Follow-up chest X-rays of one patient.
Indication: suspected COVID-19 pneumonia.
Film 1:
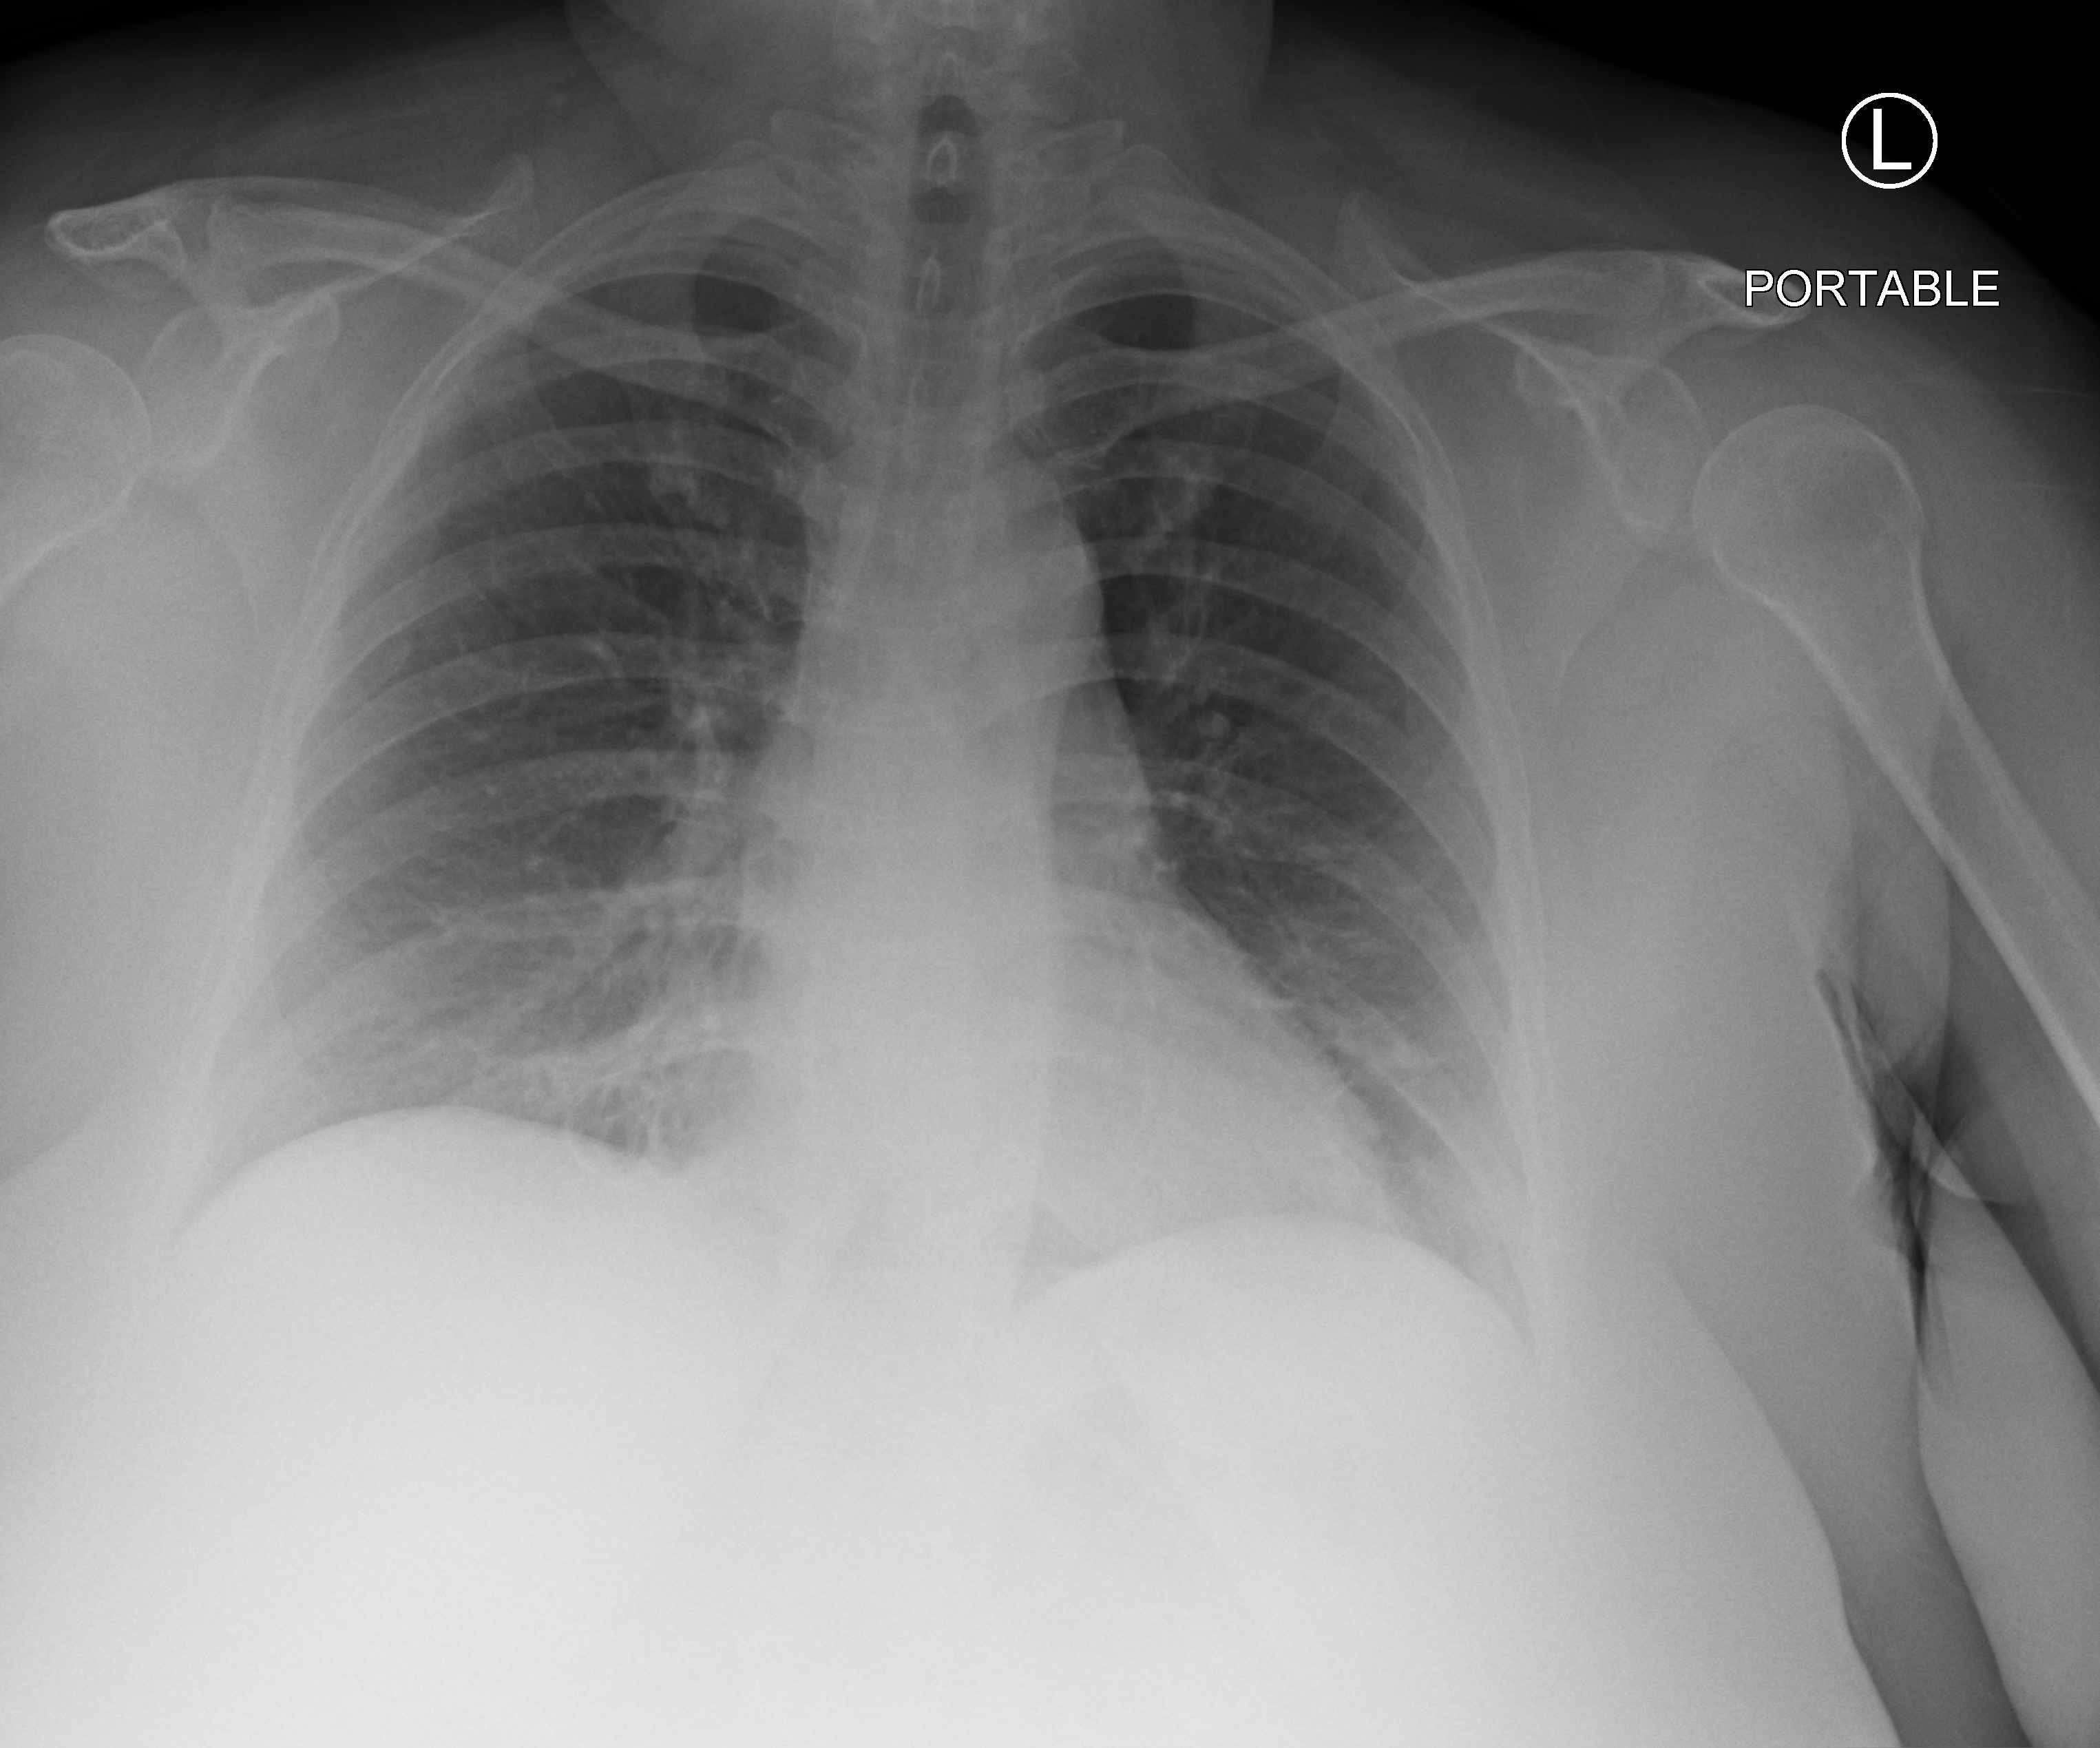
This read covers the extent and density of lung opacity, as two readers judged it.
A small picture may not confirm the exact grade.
Right lung: clear to one reader; ground-glass opacity involving under 25% to the other. Left lung: one reader saw ground-glass opacity, involving under 25%; the other saw mixed opacity, mostly ground-glass, involving under 25%.
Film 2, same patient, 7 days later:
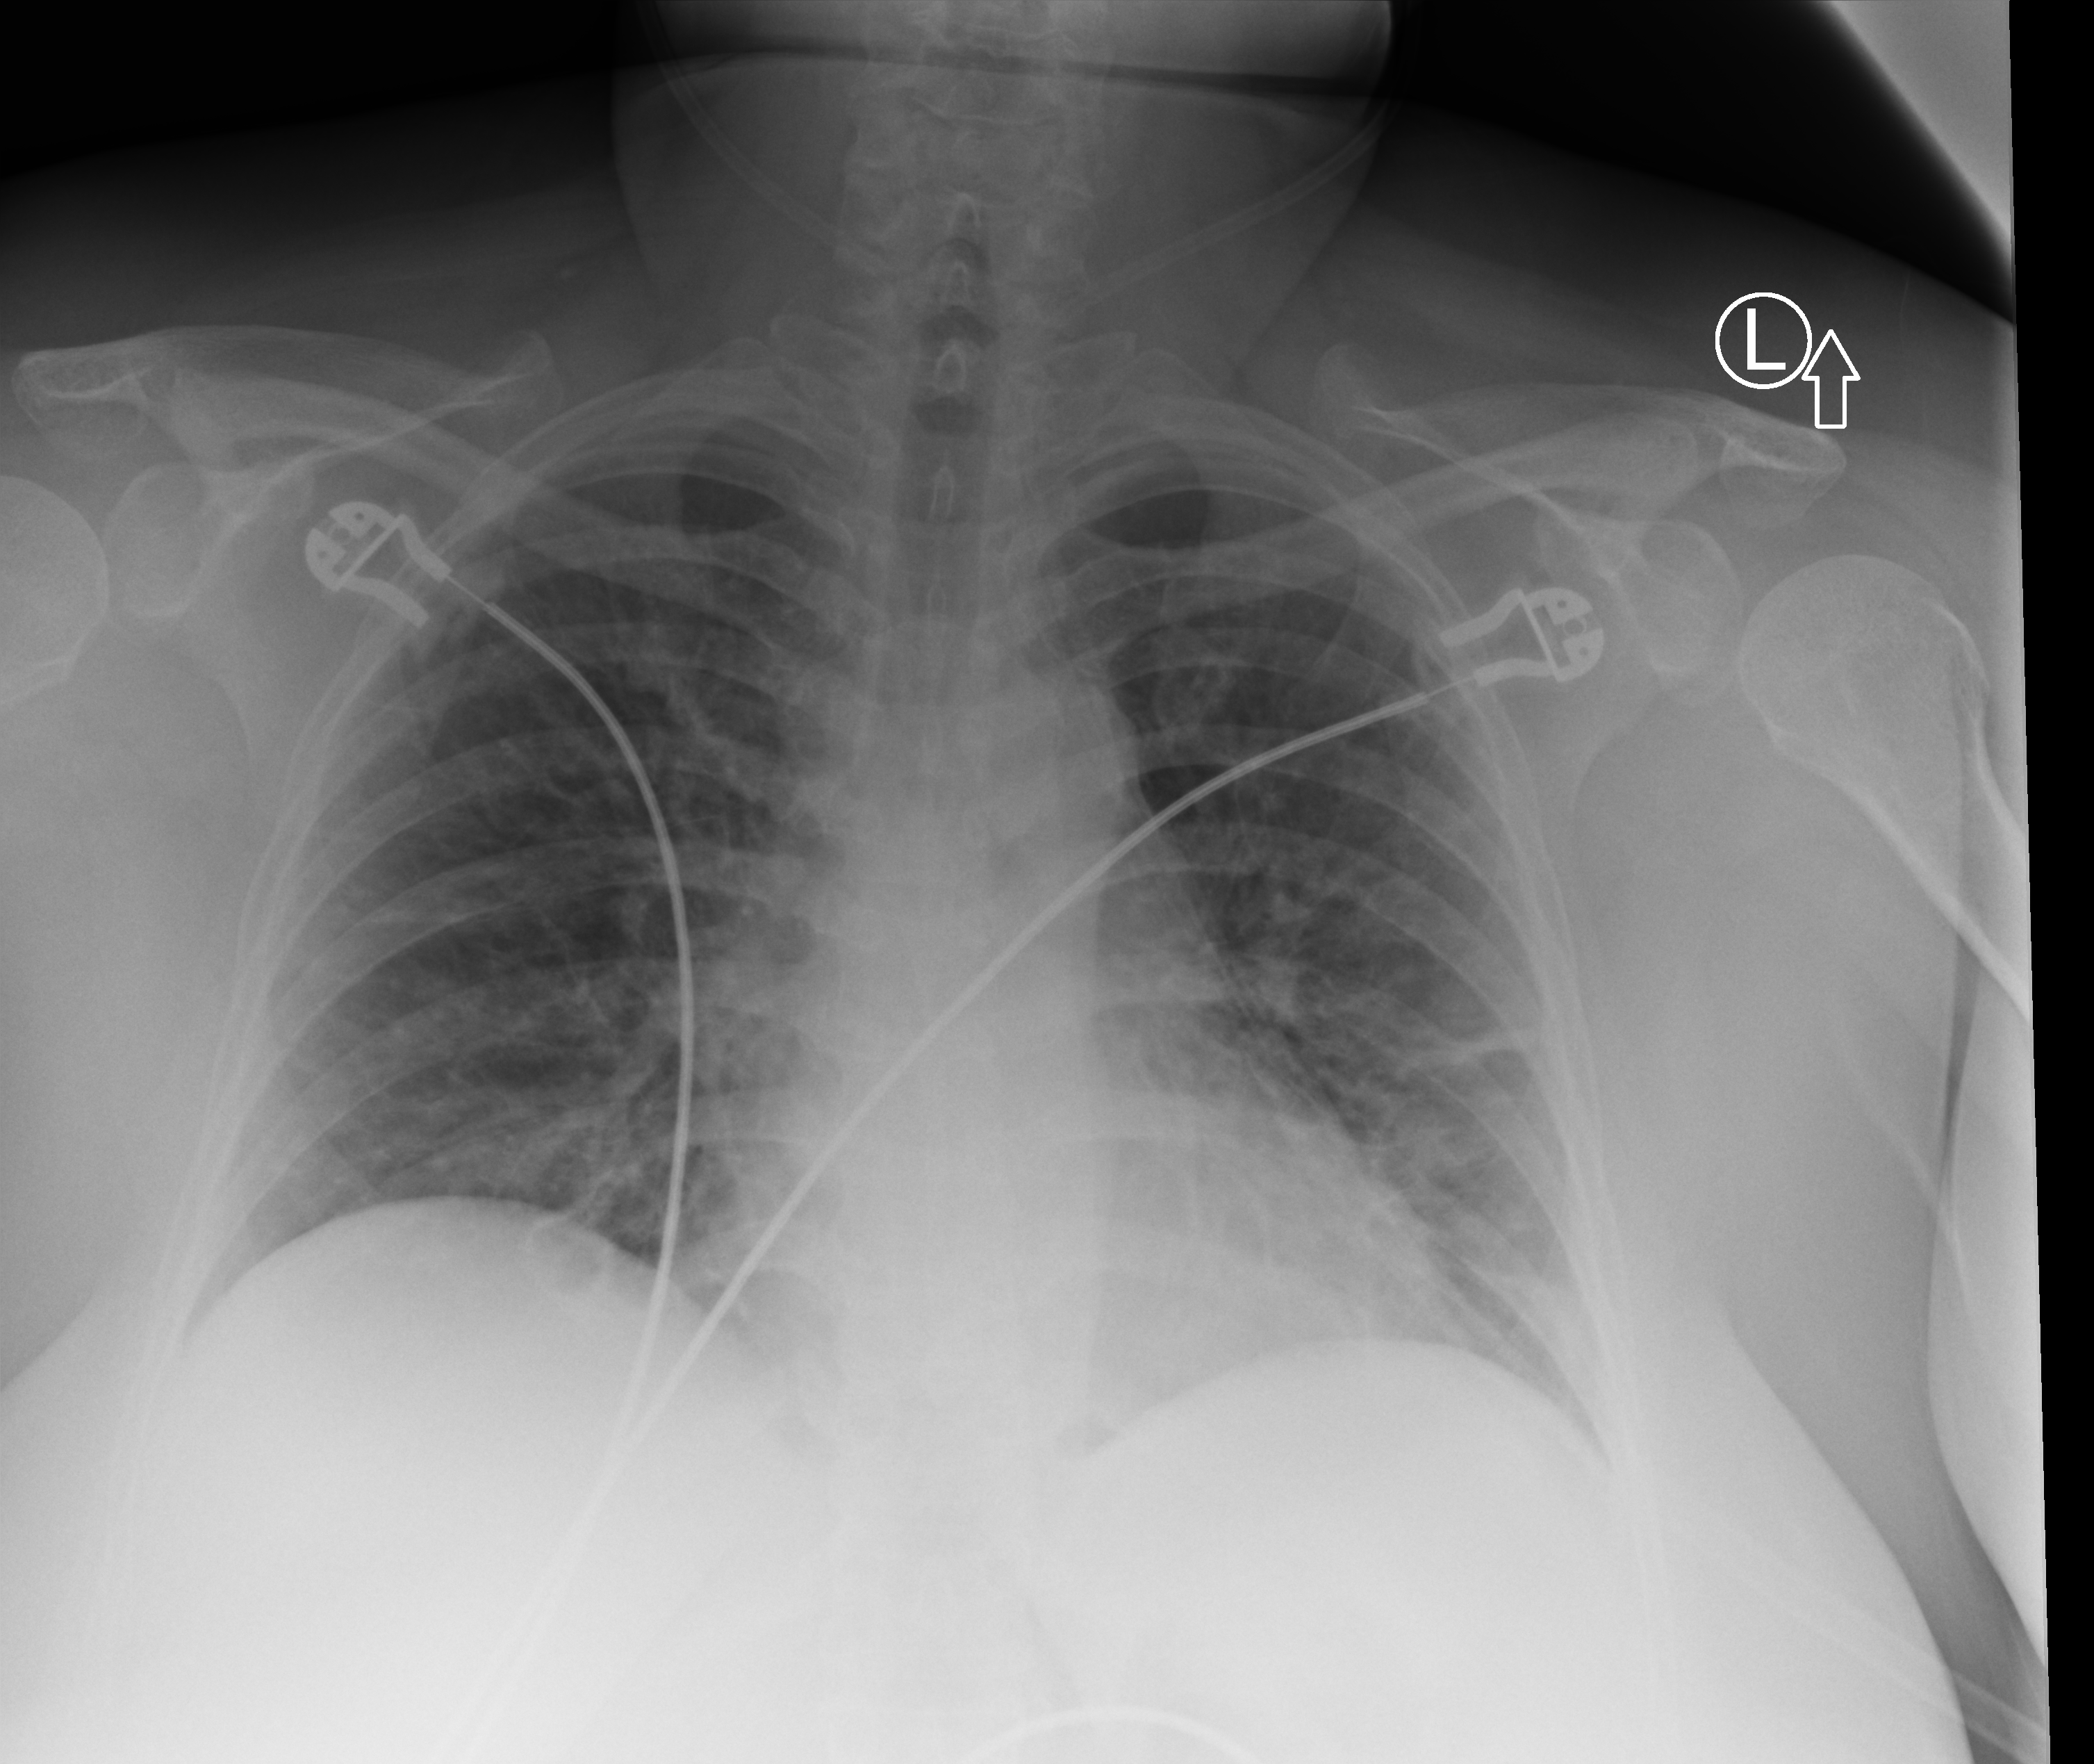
Right lung: clear to one reader; ground-glass opacity involving under 25% to the other. Left lung: one reader saw ground-glass opacity, involving under 25%; the other saw mixed opacity, mostly ground-glass, involving 25–50%.
Mean total extent rose from 1.5 of 8 on the first film to 2 on the last.